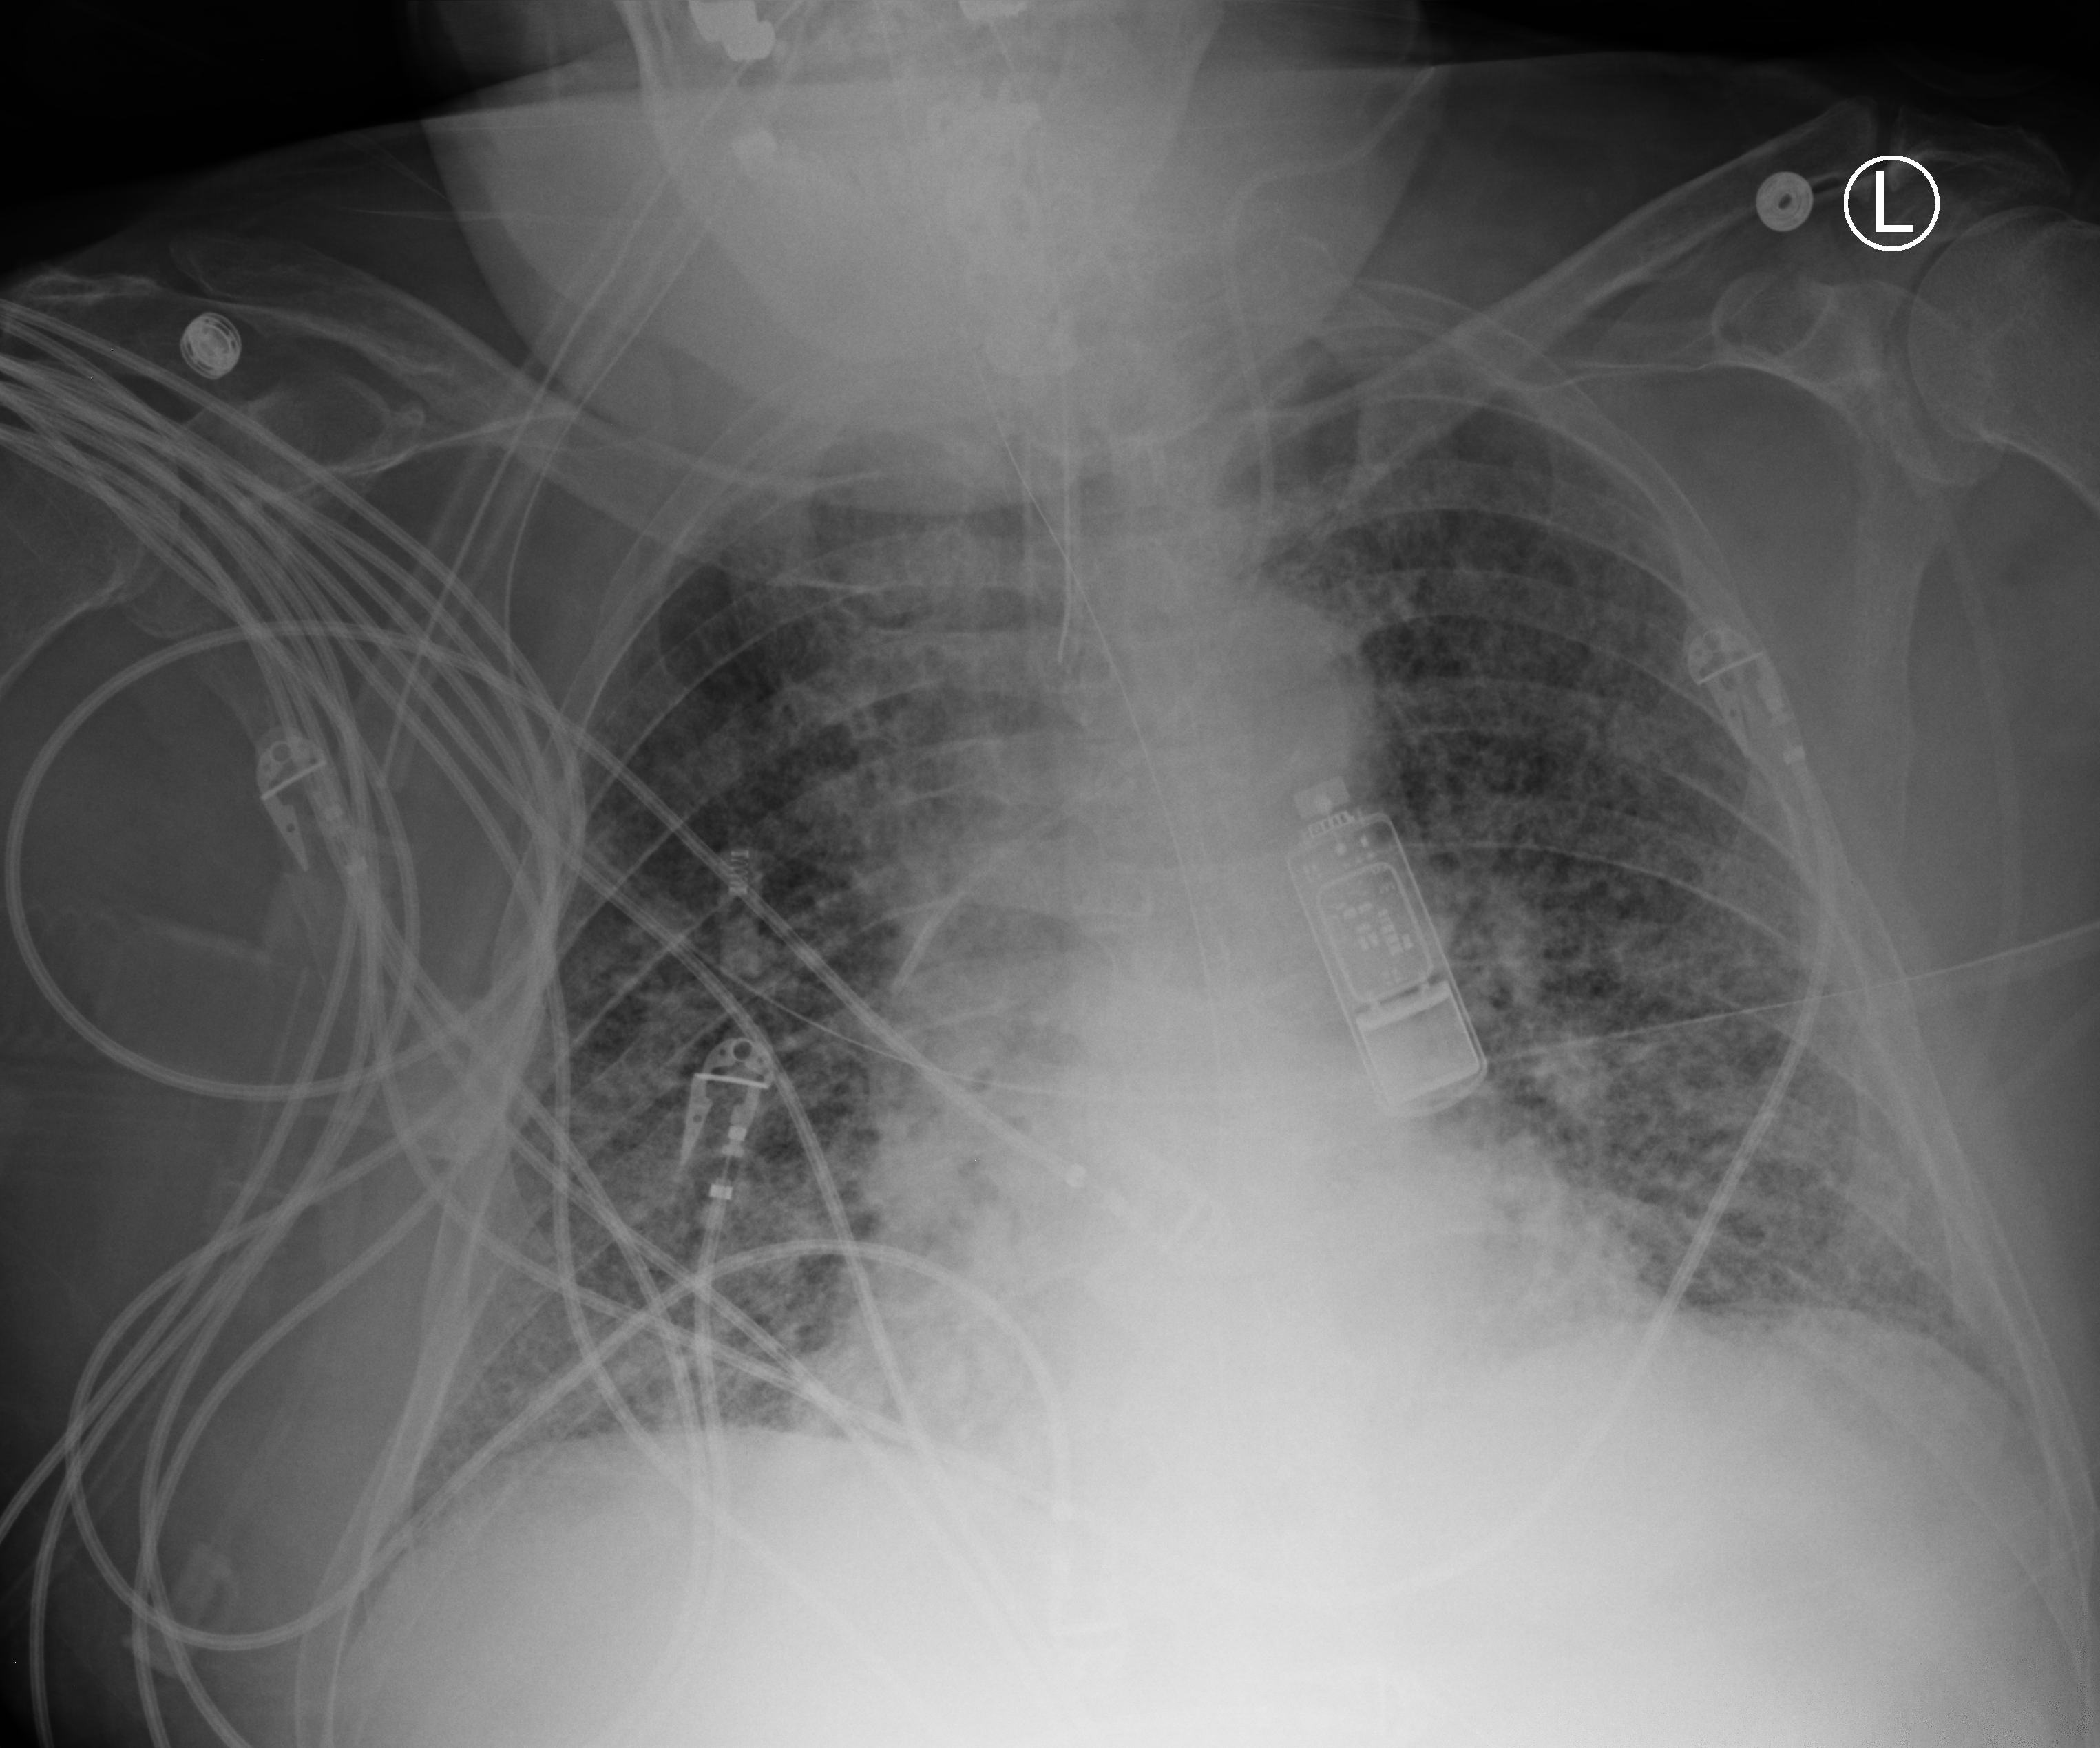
Frontal chest radiograph.
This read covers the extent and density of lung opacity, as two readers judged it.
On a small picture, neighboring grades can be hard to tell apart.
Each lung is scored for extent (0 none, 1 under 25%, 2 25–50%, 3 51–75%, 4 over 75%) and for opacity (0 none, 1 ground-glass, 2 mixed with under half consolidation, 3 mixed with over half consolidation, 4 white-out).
Reader 1: extent right 4, left 4 (total 8); opacity right 1, left 1 (total 2).
Reader 2: extent right 4, left 4 (total 8); opacity right 1, left 1 (total 2).